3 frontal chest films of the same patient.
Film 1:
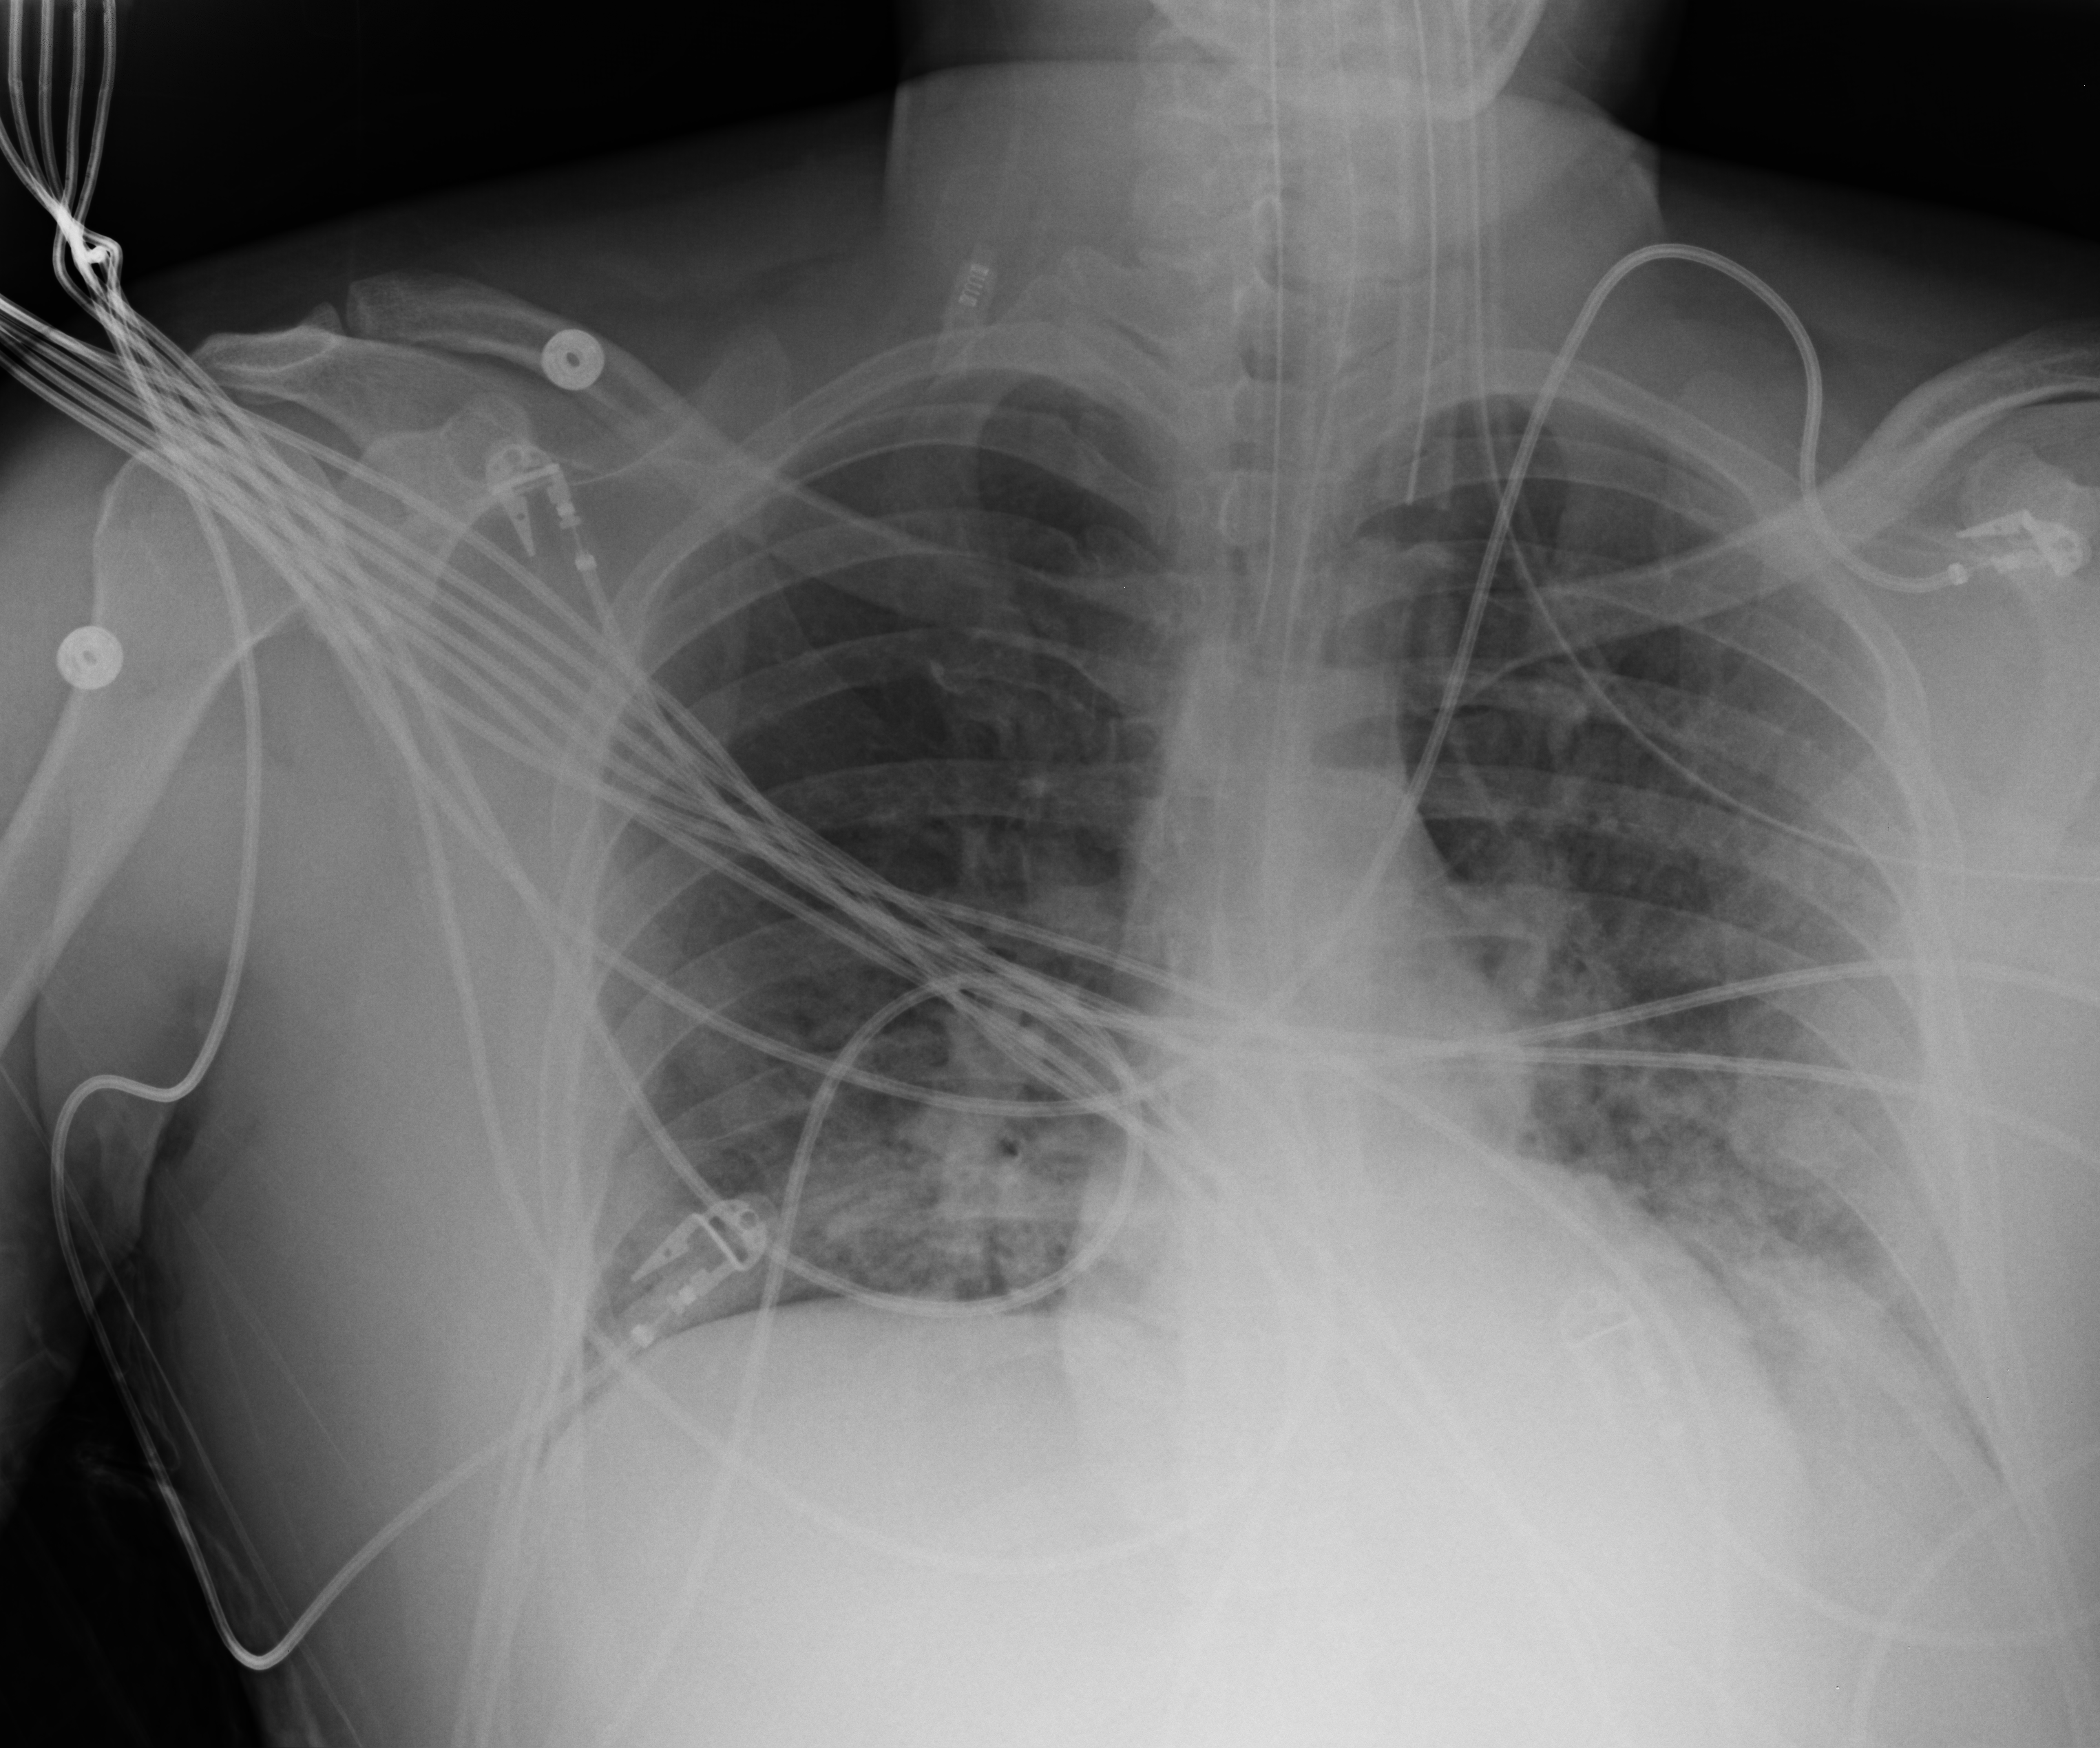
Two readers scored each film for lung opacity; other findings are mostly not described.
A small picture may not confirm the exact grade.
Right lung: one reader saw mixed opacity, mostly ground-glass, involving 25–50%; the other saw ground-glass opacity, involving under 25%. Left lung: mixed opacity, mostly ground-glass, involving up to 50% (readers differ).
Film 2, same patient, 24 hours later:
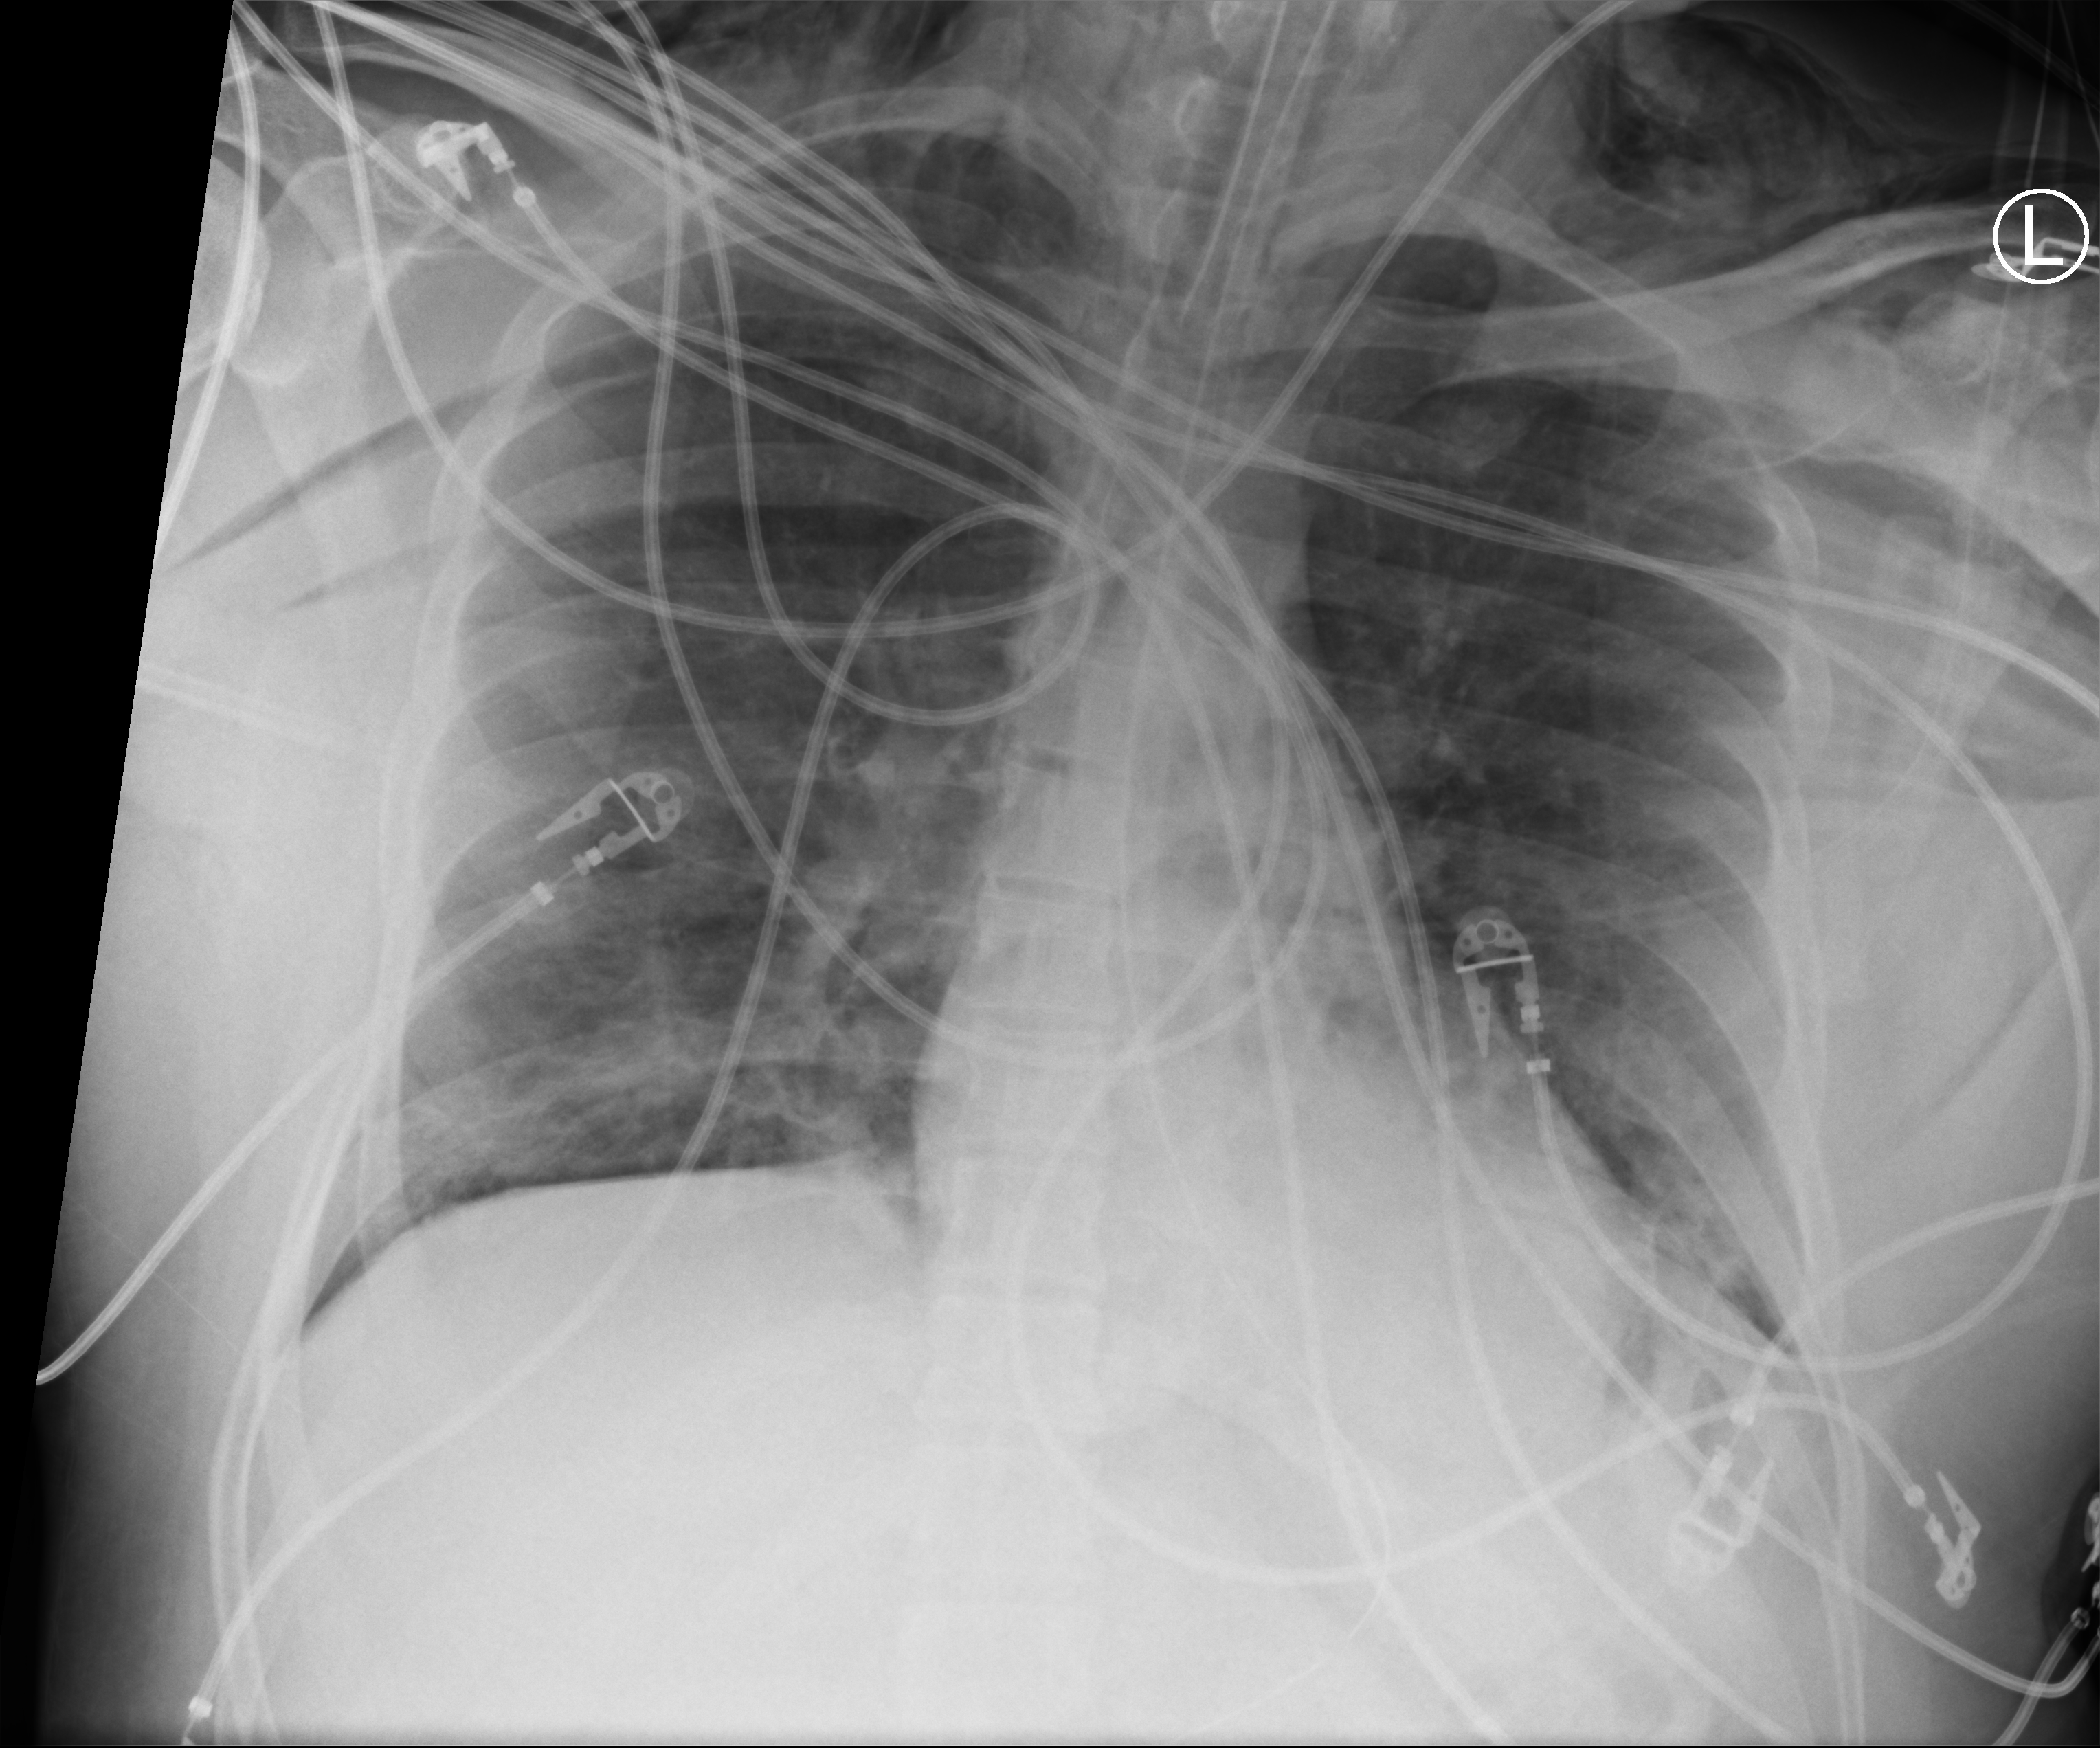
Right lung: ground-glass opacity, involving under 25%. Left lung: one reader saw mixed opacity, mostly ground-glass, involving under 25%; the other saw ground-glass opacity, involving under 25%.
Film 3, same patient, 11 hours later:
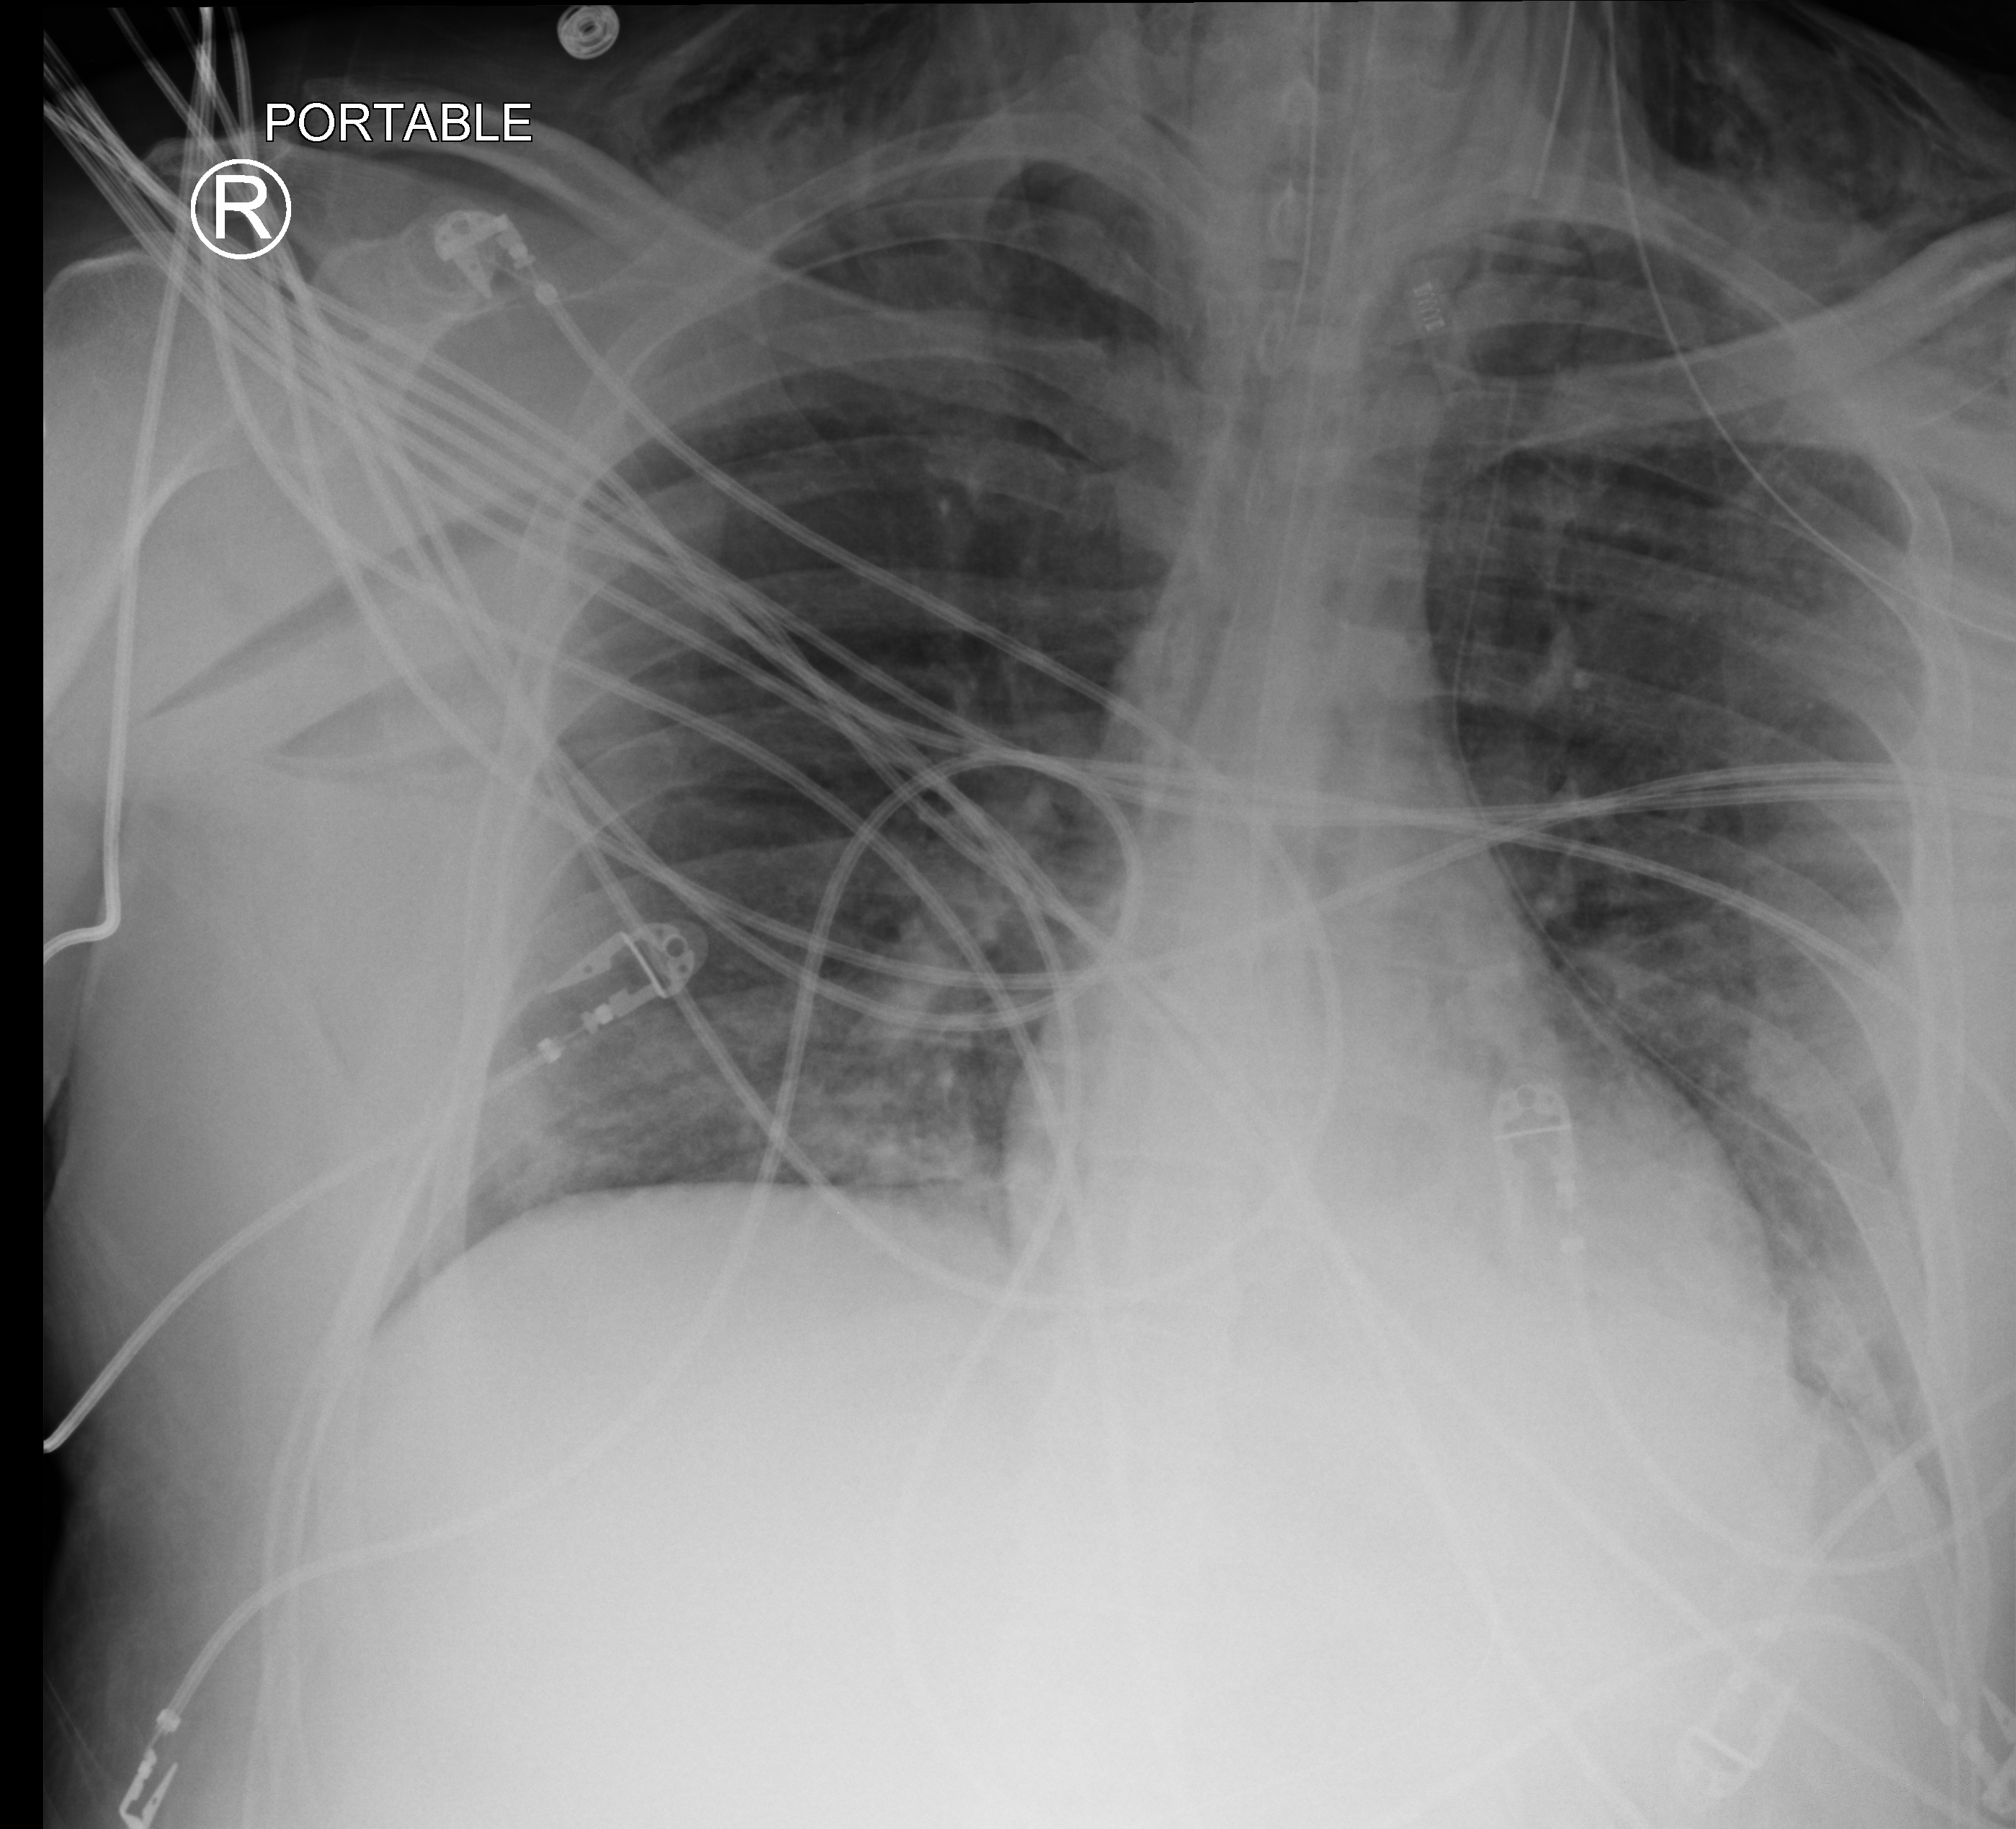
Right lung: ground-glass opacity, involving under 25%. Left lung: ground-glass opacity, involving up to 50% (readers differ).
Mean total extent fell from 3 of 8 on the first film to 2.5 on the last.